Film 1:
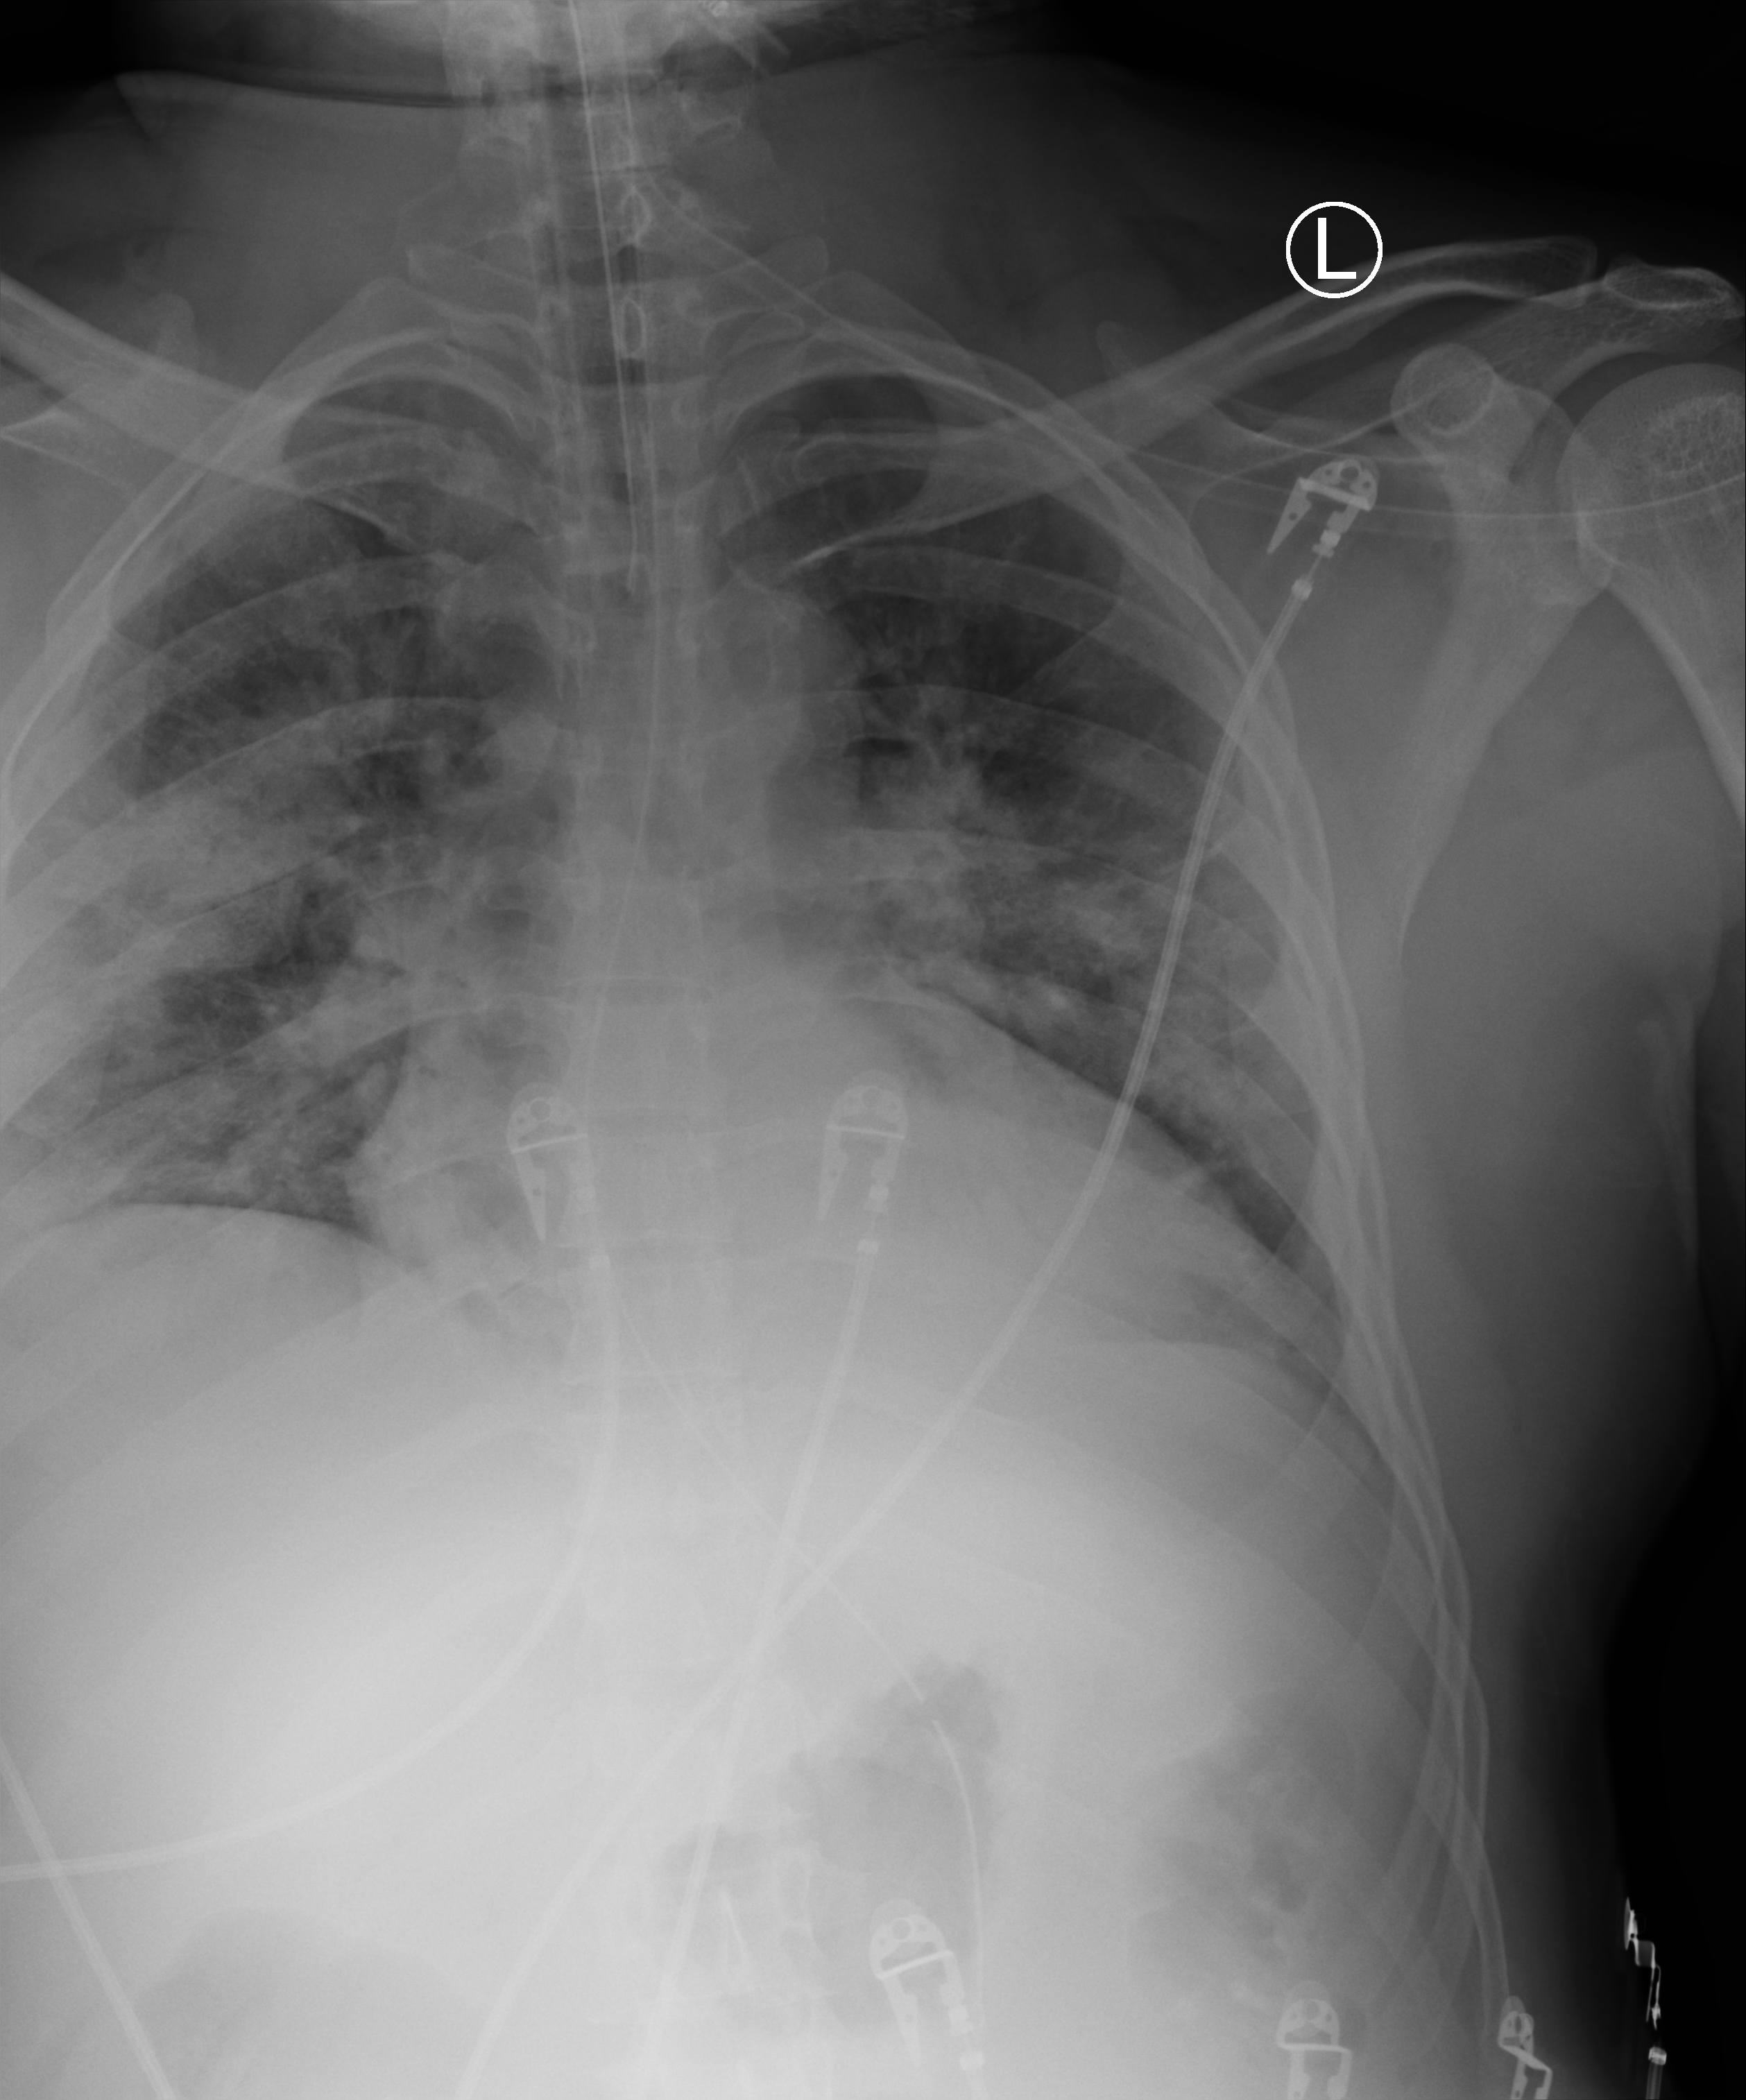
Frontal chest radiograph.
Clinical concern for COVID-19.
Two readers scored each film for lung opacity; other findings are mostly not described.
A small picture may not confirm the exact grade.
Right lung: one reader saw mixed opacity, mostly ground-glass, involving over 75%; the other saw mixed opacity, mostly consolidation, involving 51–75%. Left lung: mixed opacity, mostly ground-glass, involving 25–75% (readers differ).
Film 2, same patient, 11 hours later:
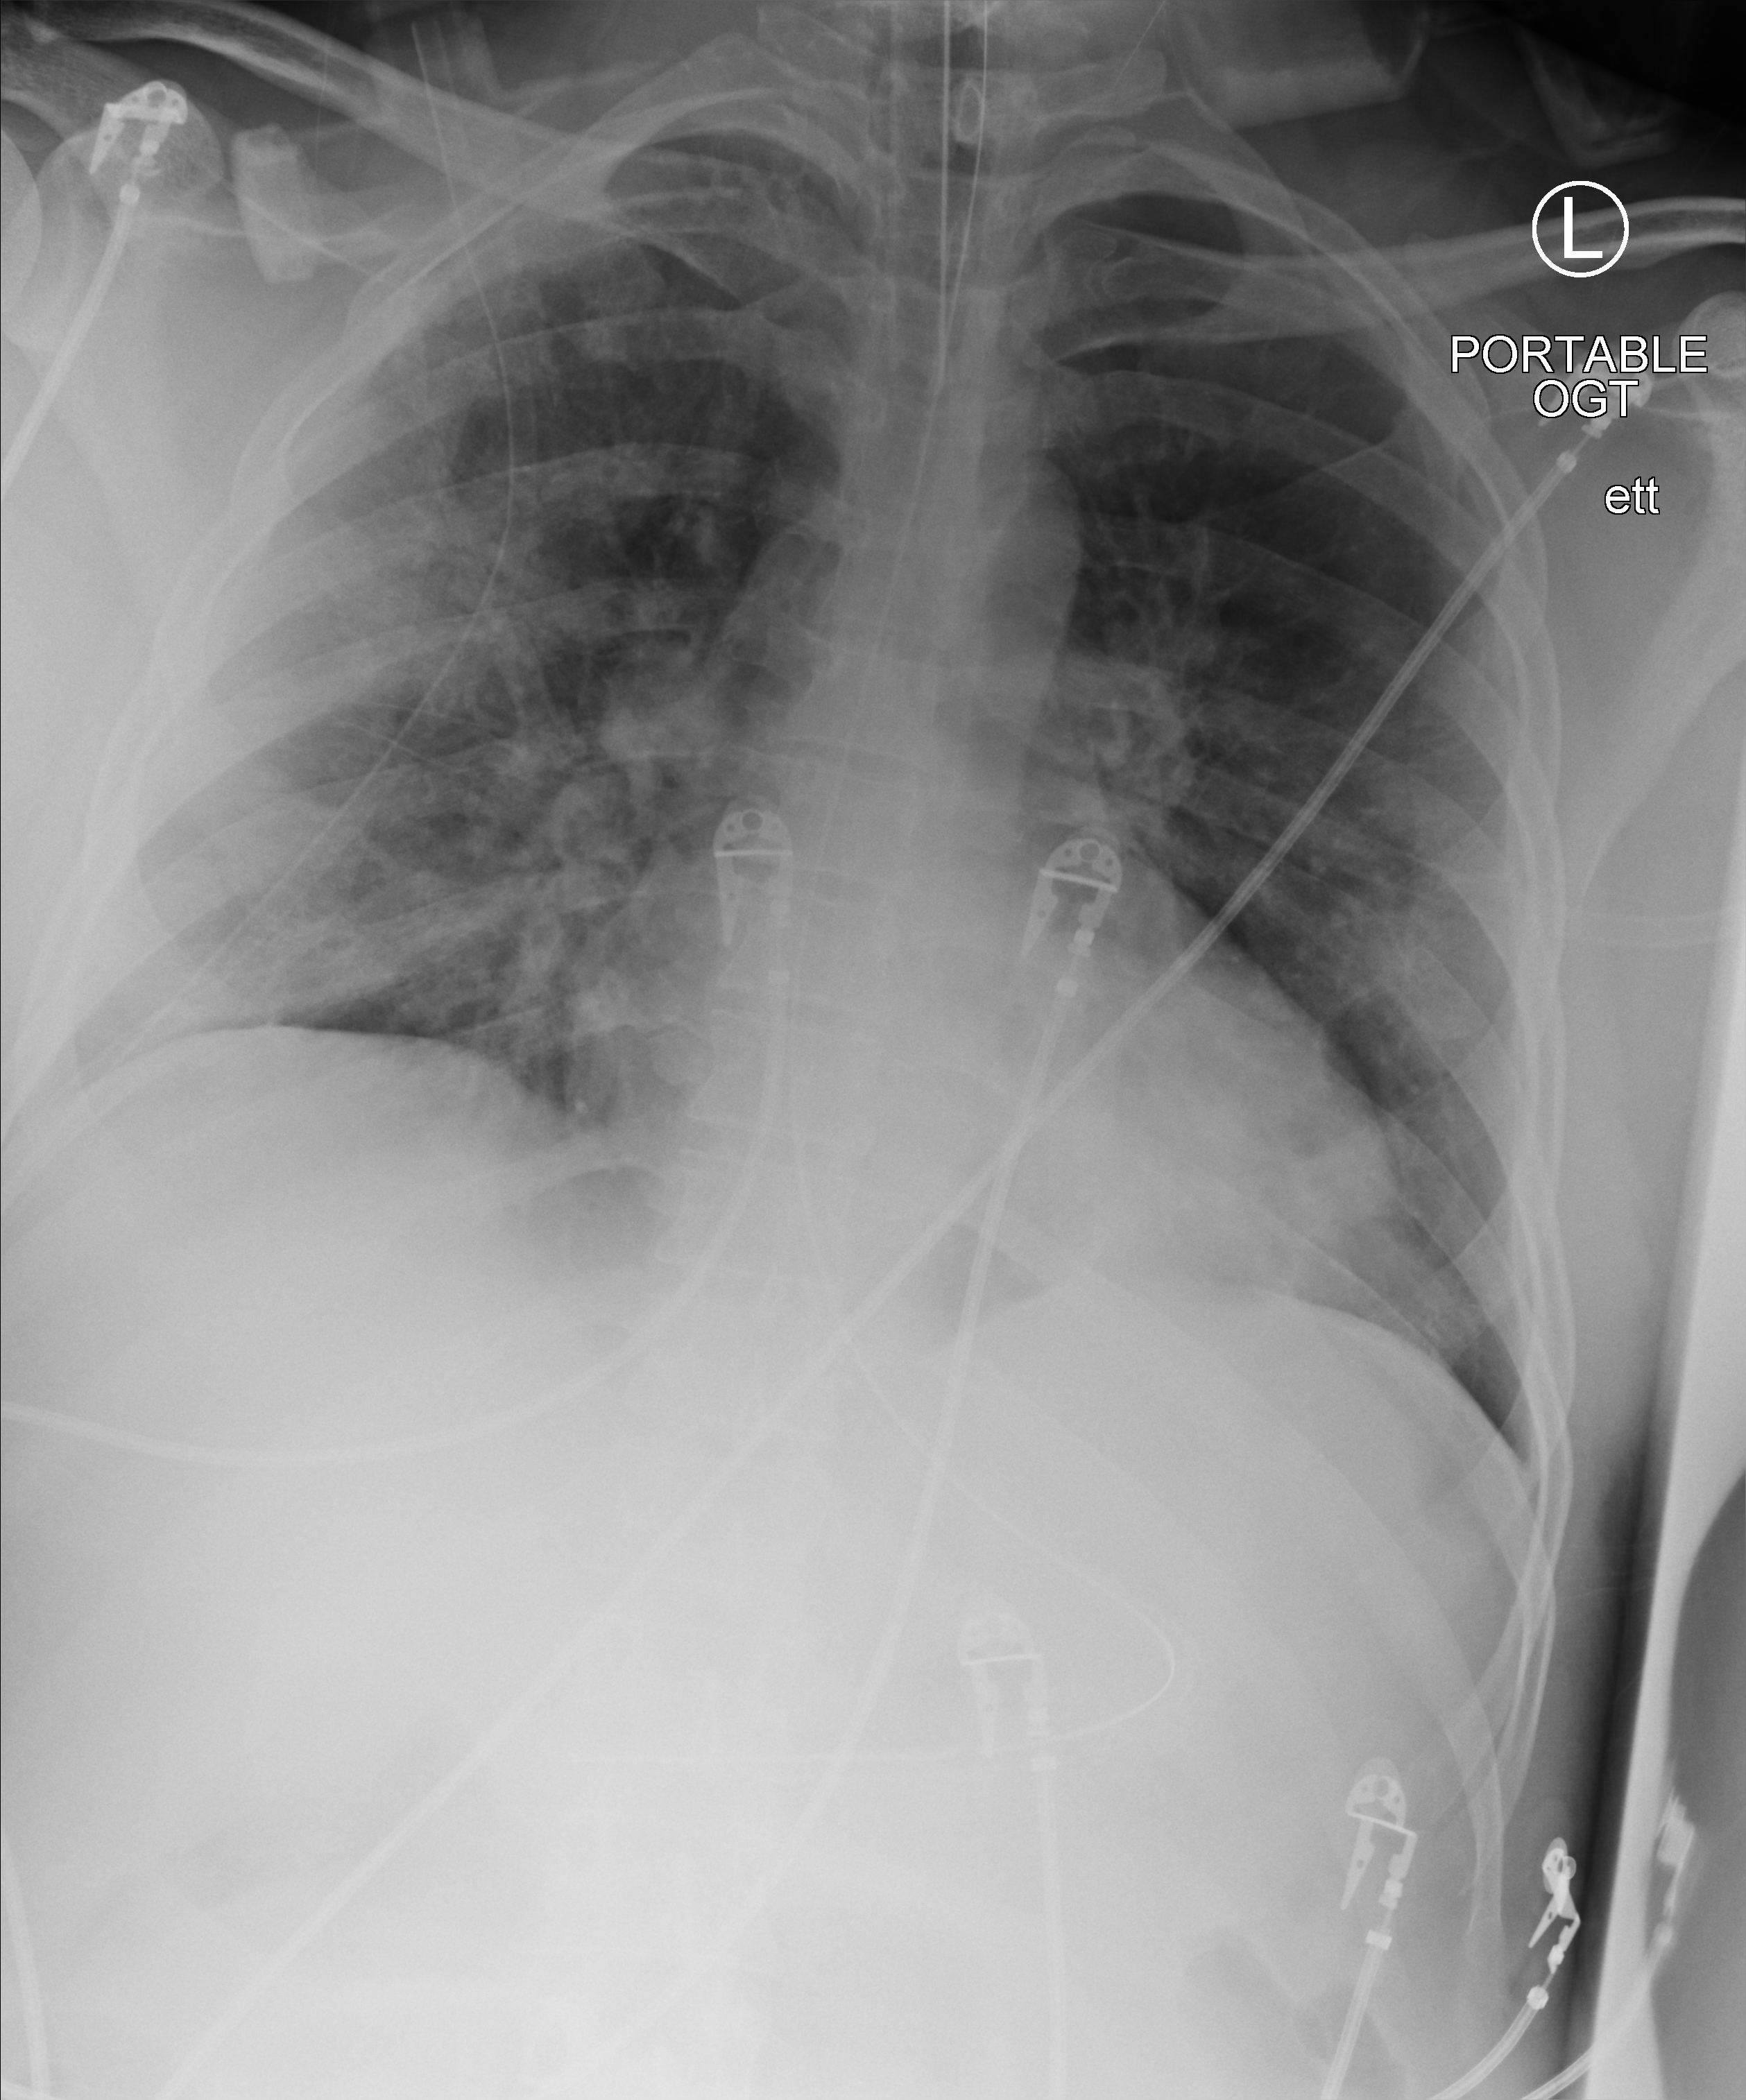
Right lung: ground-glass opacity, involving 51–75%. Left lung: one reader saw ground-glass opacity, involving under 25%; the other saw mixed opacity, mostly ground-glass, involving under 25%.
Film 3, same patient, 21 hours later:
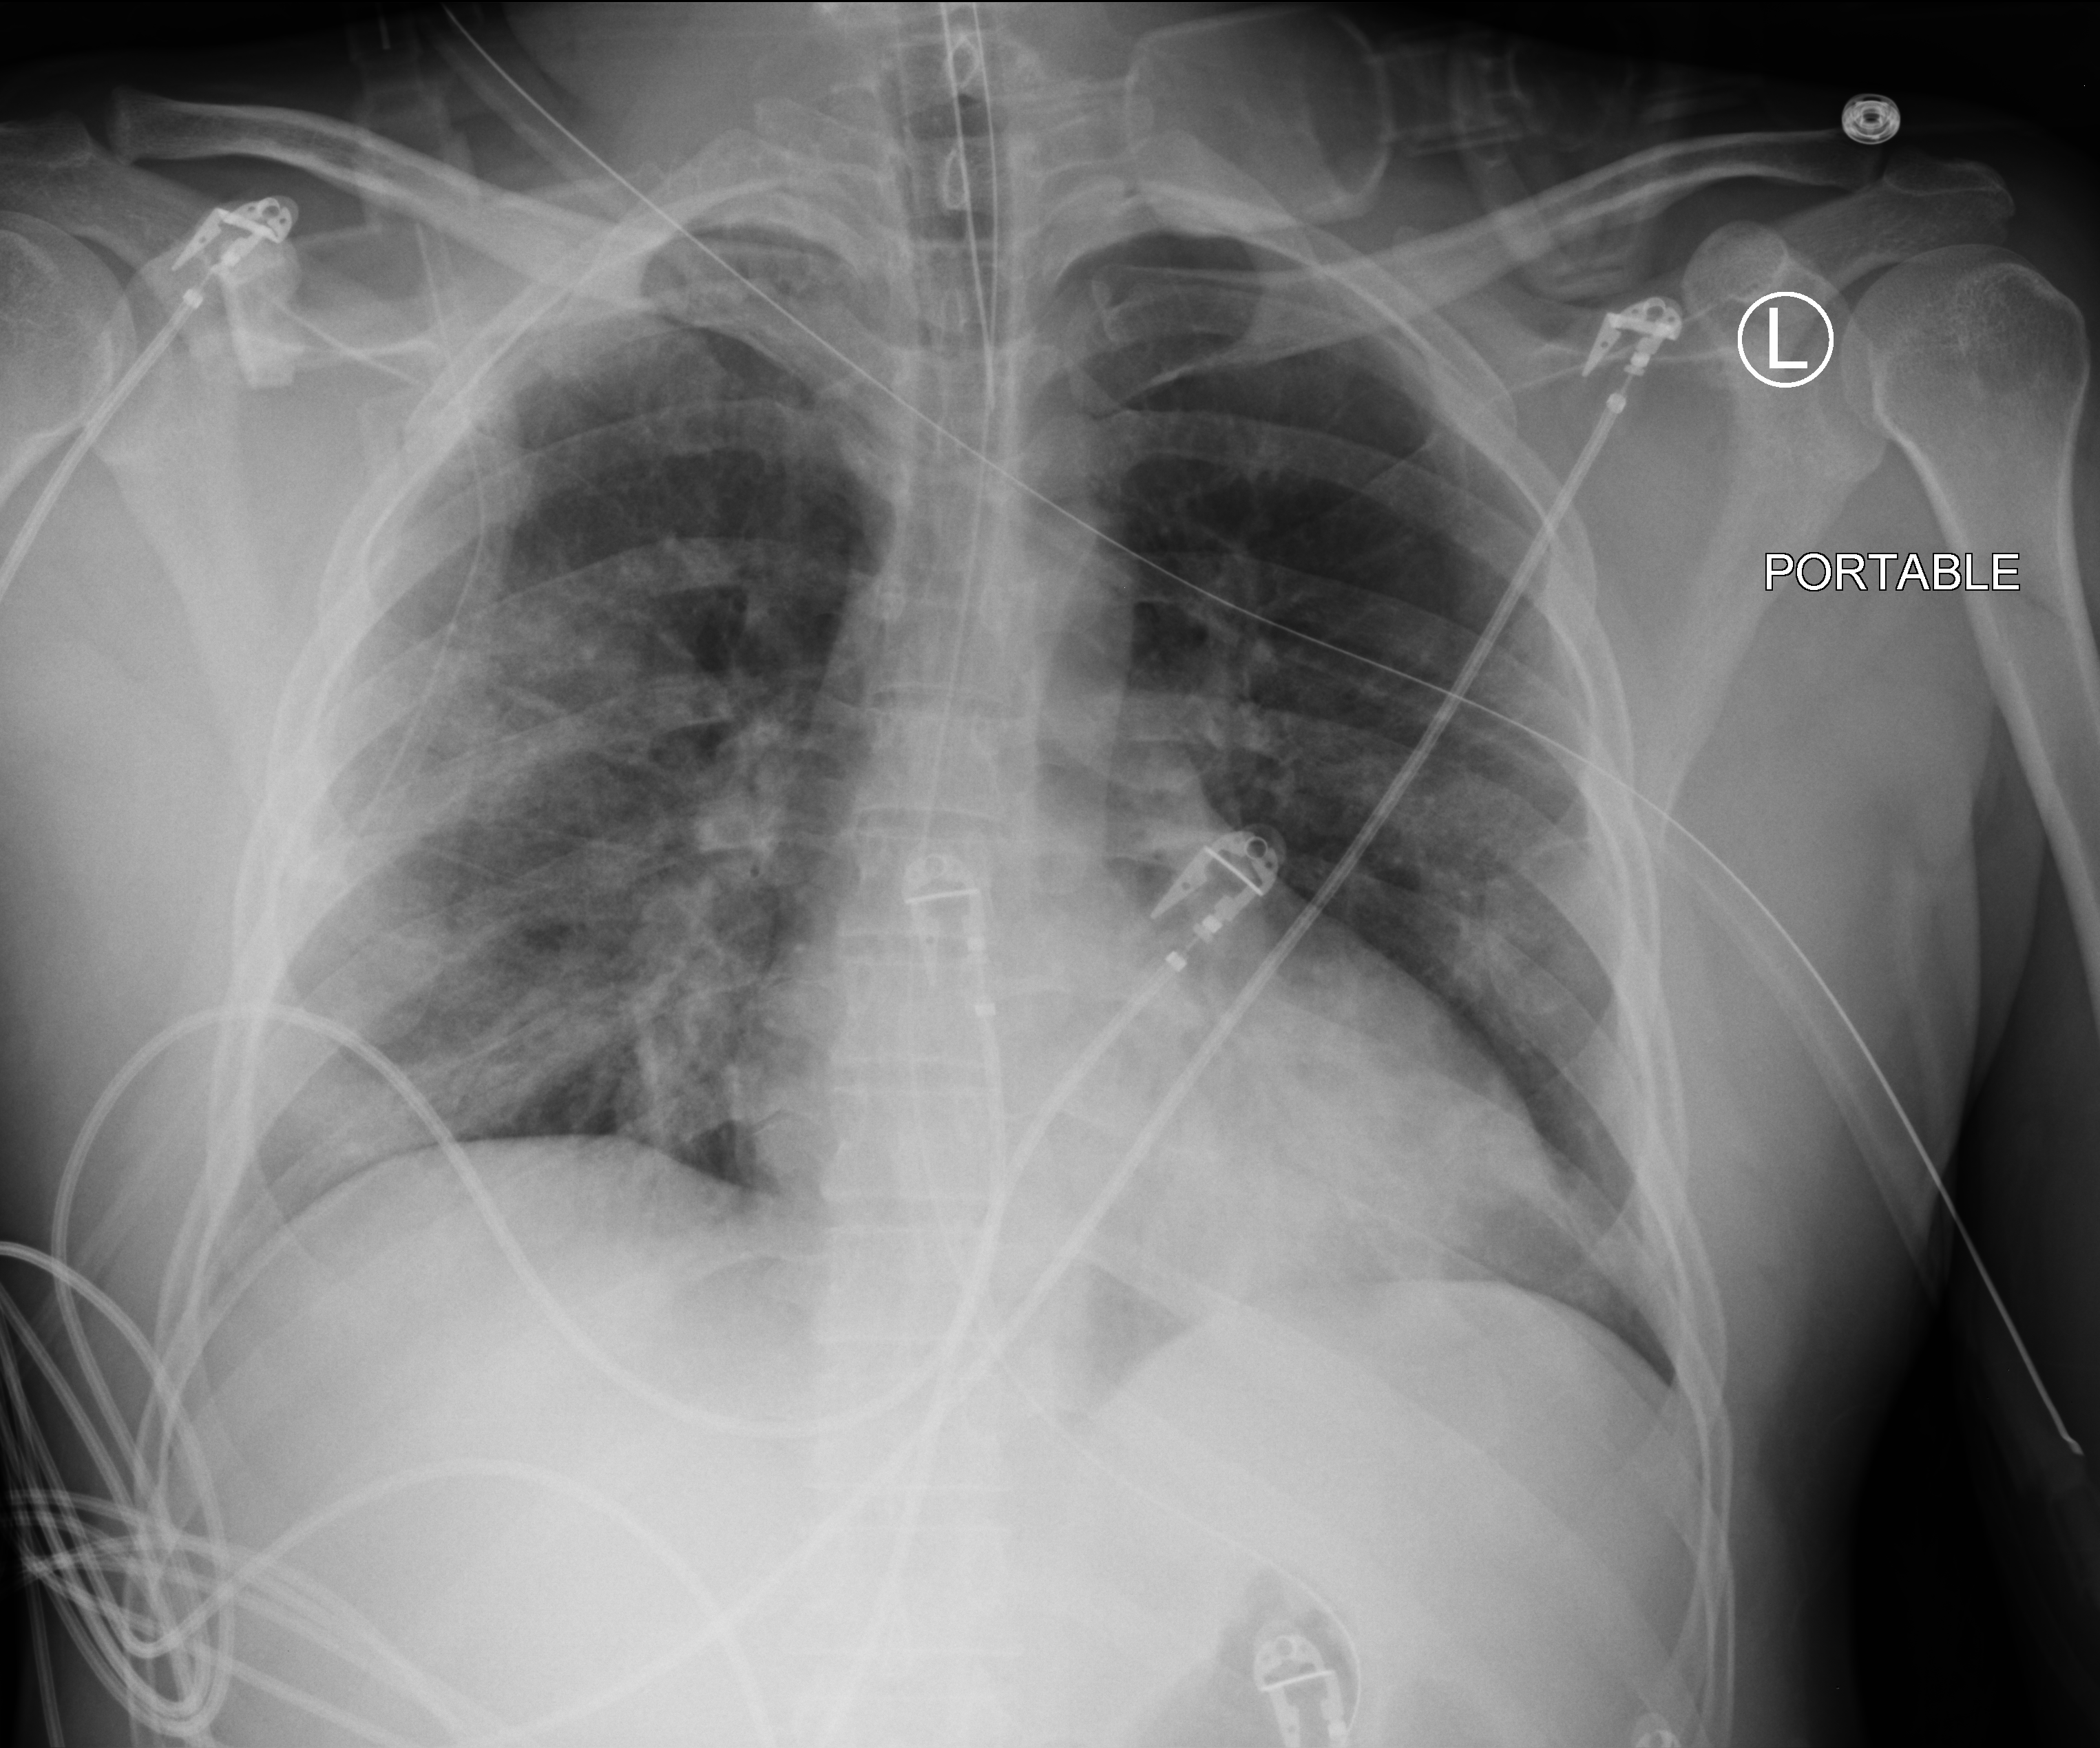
Right lung: one reader saw ground-glass opacity, involving 51–75%; the other saw mixed opacity, mostly ground-glass, involving 25–50%. Left lung: one reader saw ground-glass opacity, involving 25–50%; the other saw mixed opacity, mostly ground-glass, involving 25–50%.
Mean total extent fell from 6 of 8 on the first film to 4.5 on the last.